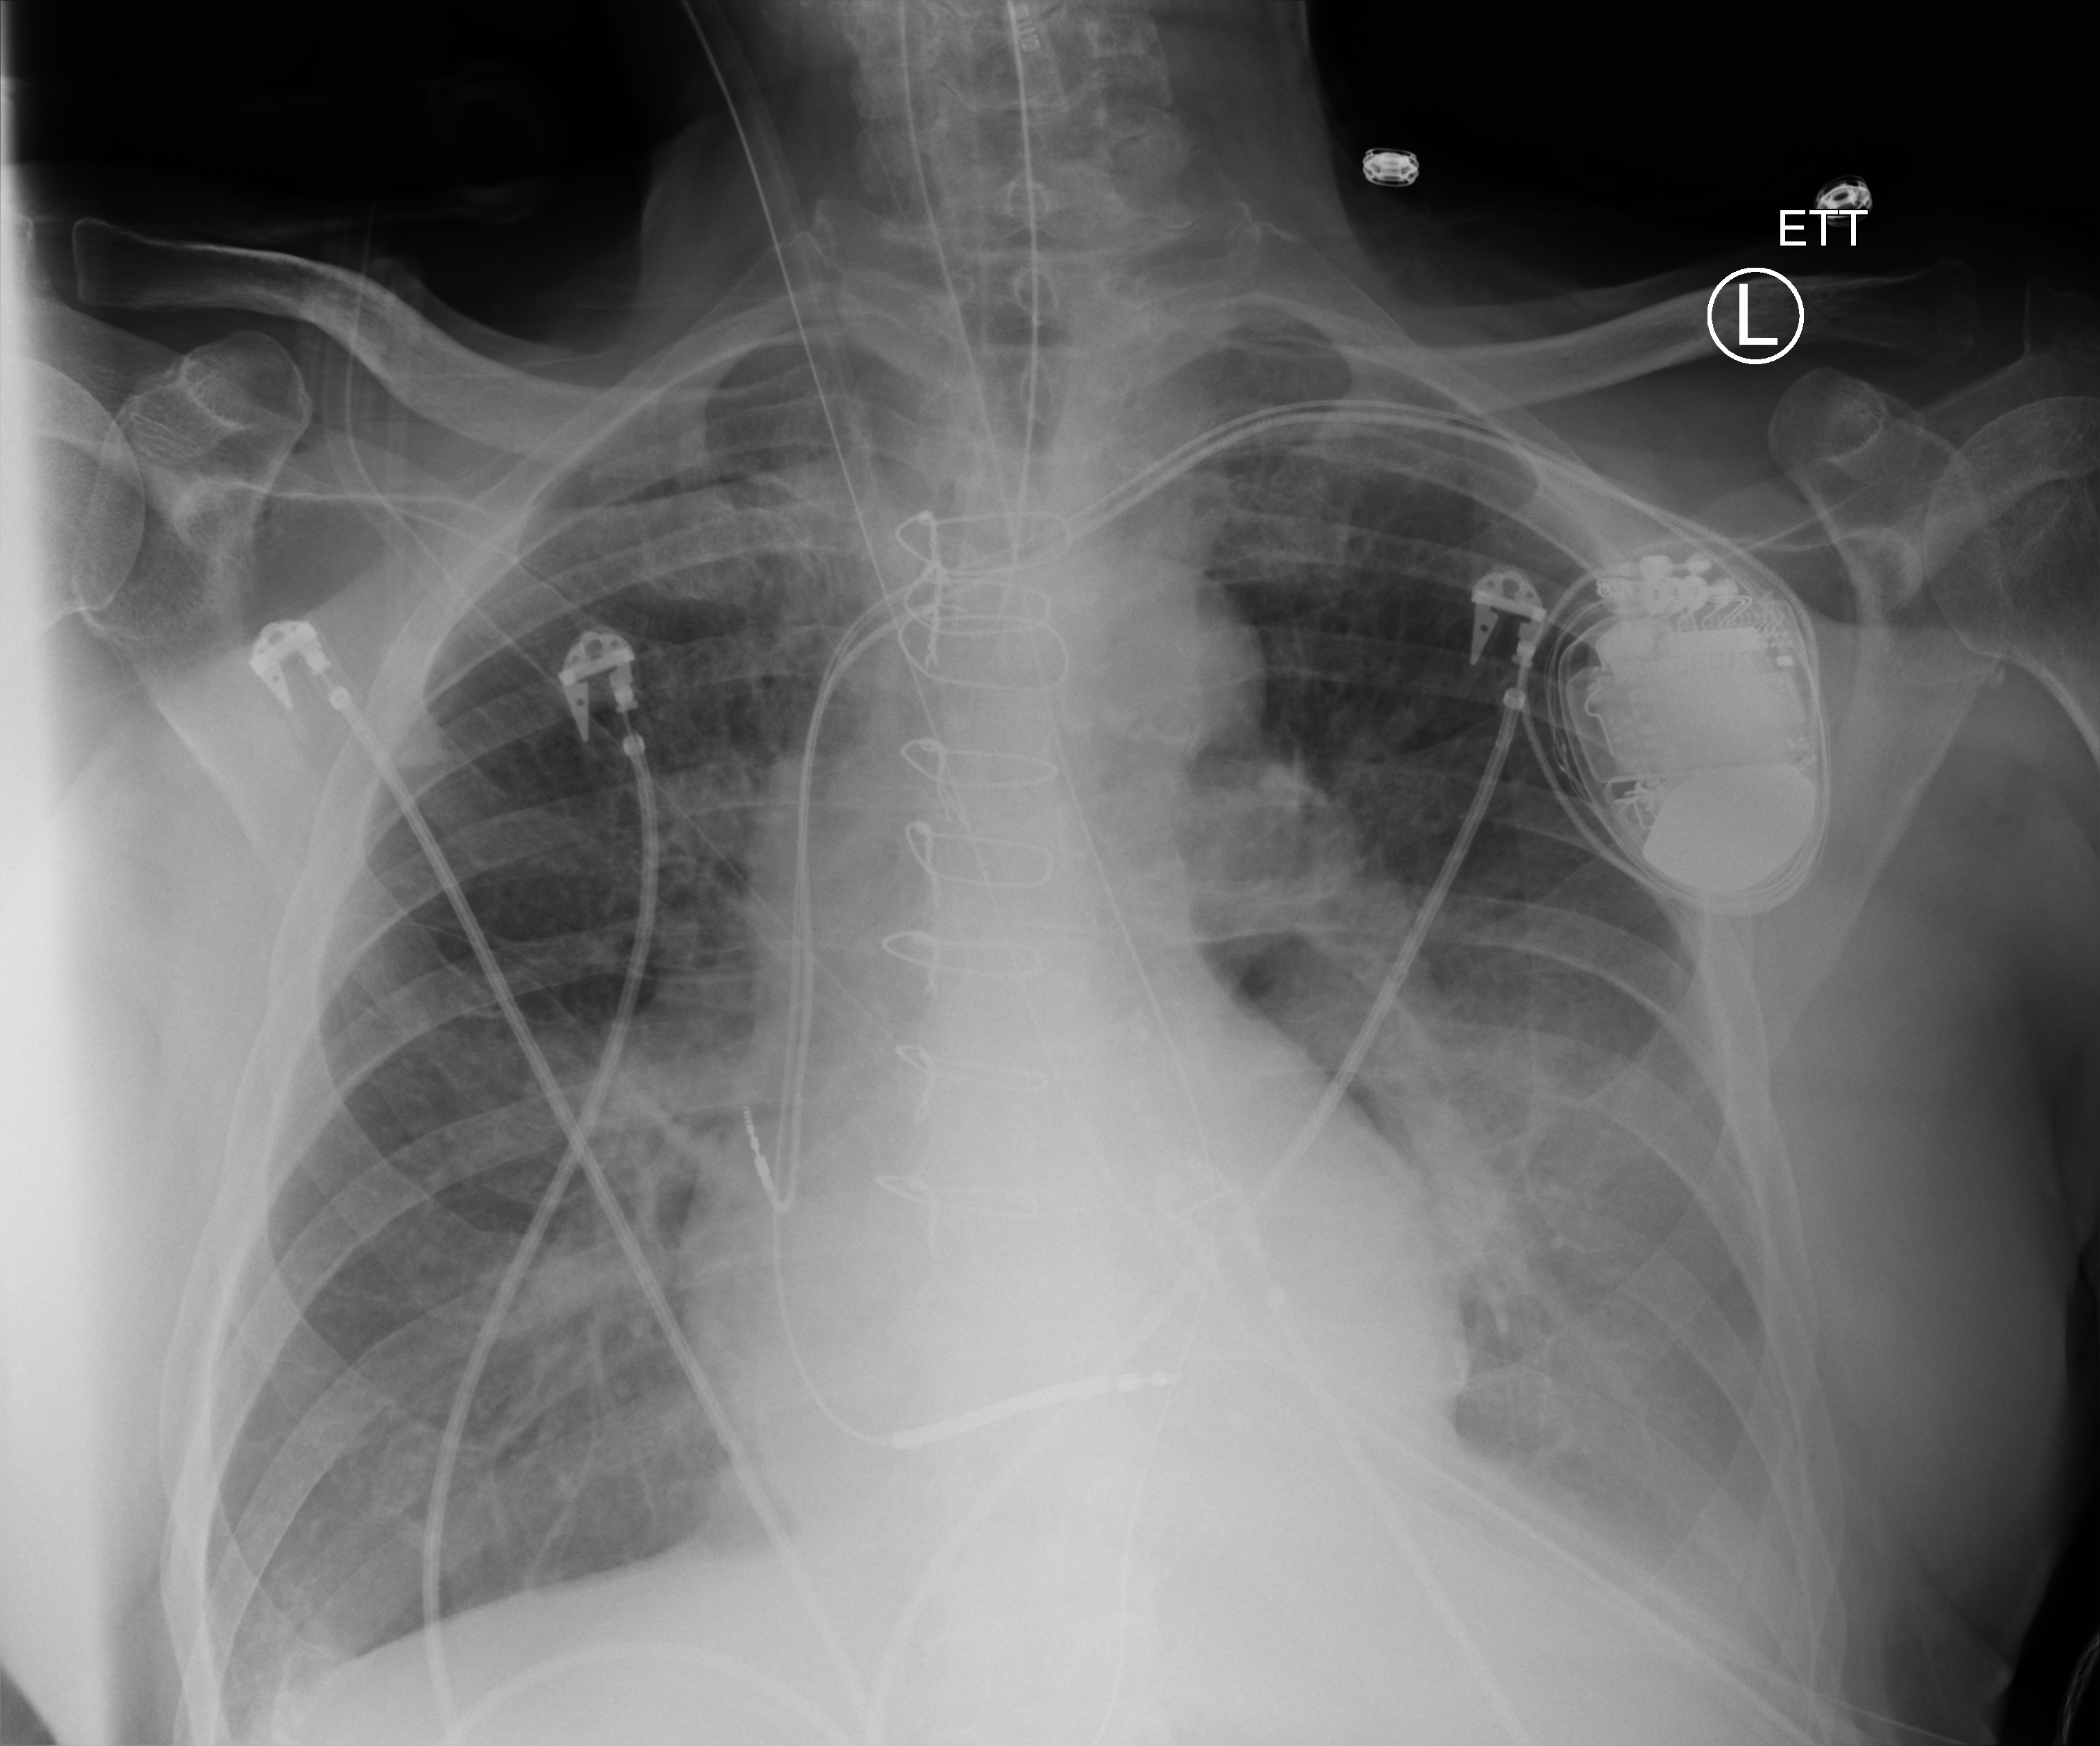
Frontal chest film.
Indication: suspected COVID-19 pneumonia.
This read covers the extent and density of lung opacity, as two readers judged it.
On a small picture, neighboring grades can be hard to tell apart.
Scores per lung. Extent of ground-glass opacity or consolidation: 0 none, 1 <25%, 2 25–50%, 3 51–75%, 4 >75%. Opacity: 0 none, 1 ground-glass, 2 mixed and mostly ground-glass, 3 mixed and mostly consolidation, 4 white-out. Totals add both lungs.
Reader 1: extent right 2, left 2 (total 4); opacity right 1, left 1 (total 2).
Reader 2: extent right 2, left 3 (total 5); opacity right 1, left 1 (total 2).